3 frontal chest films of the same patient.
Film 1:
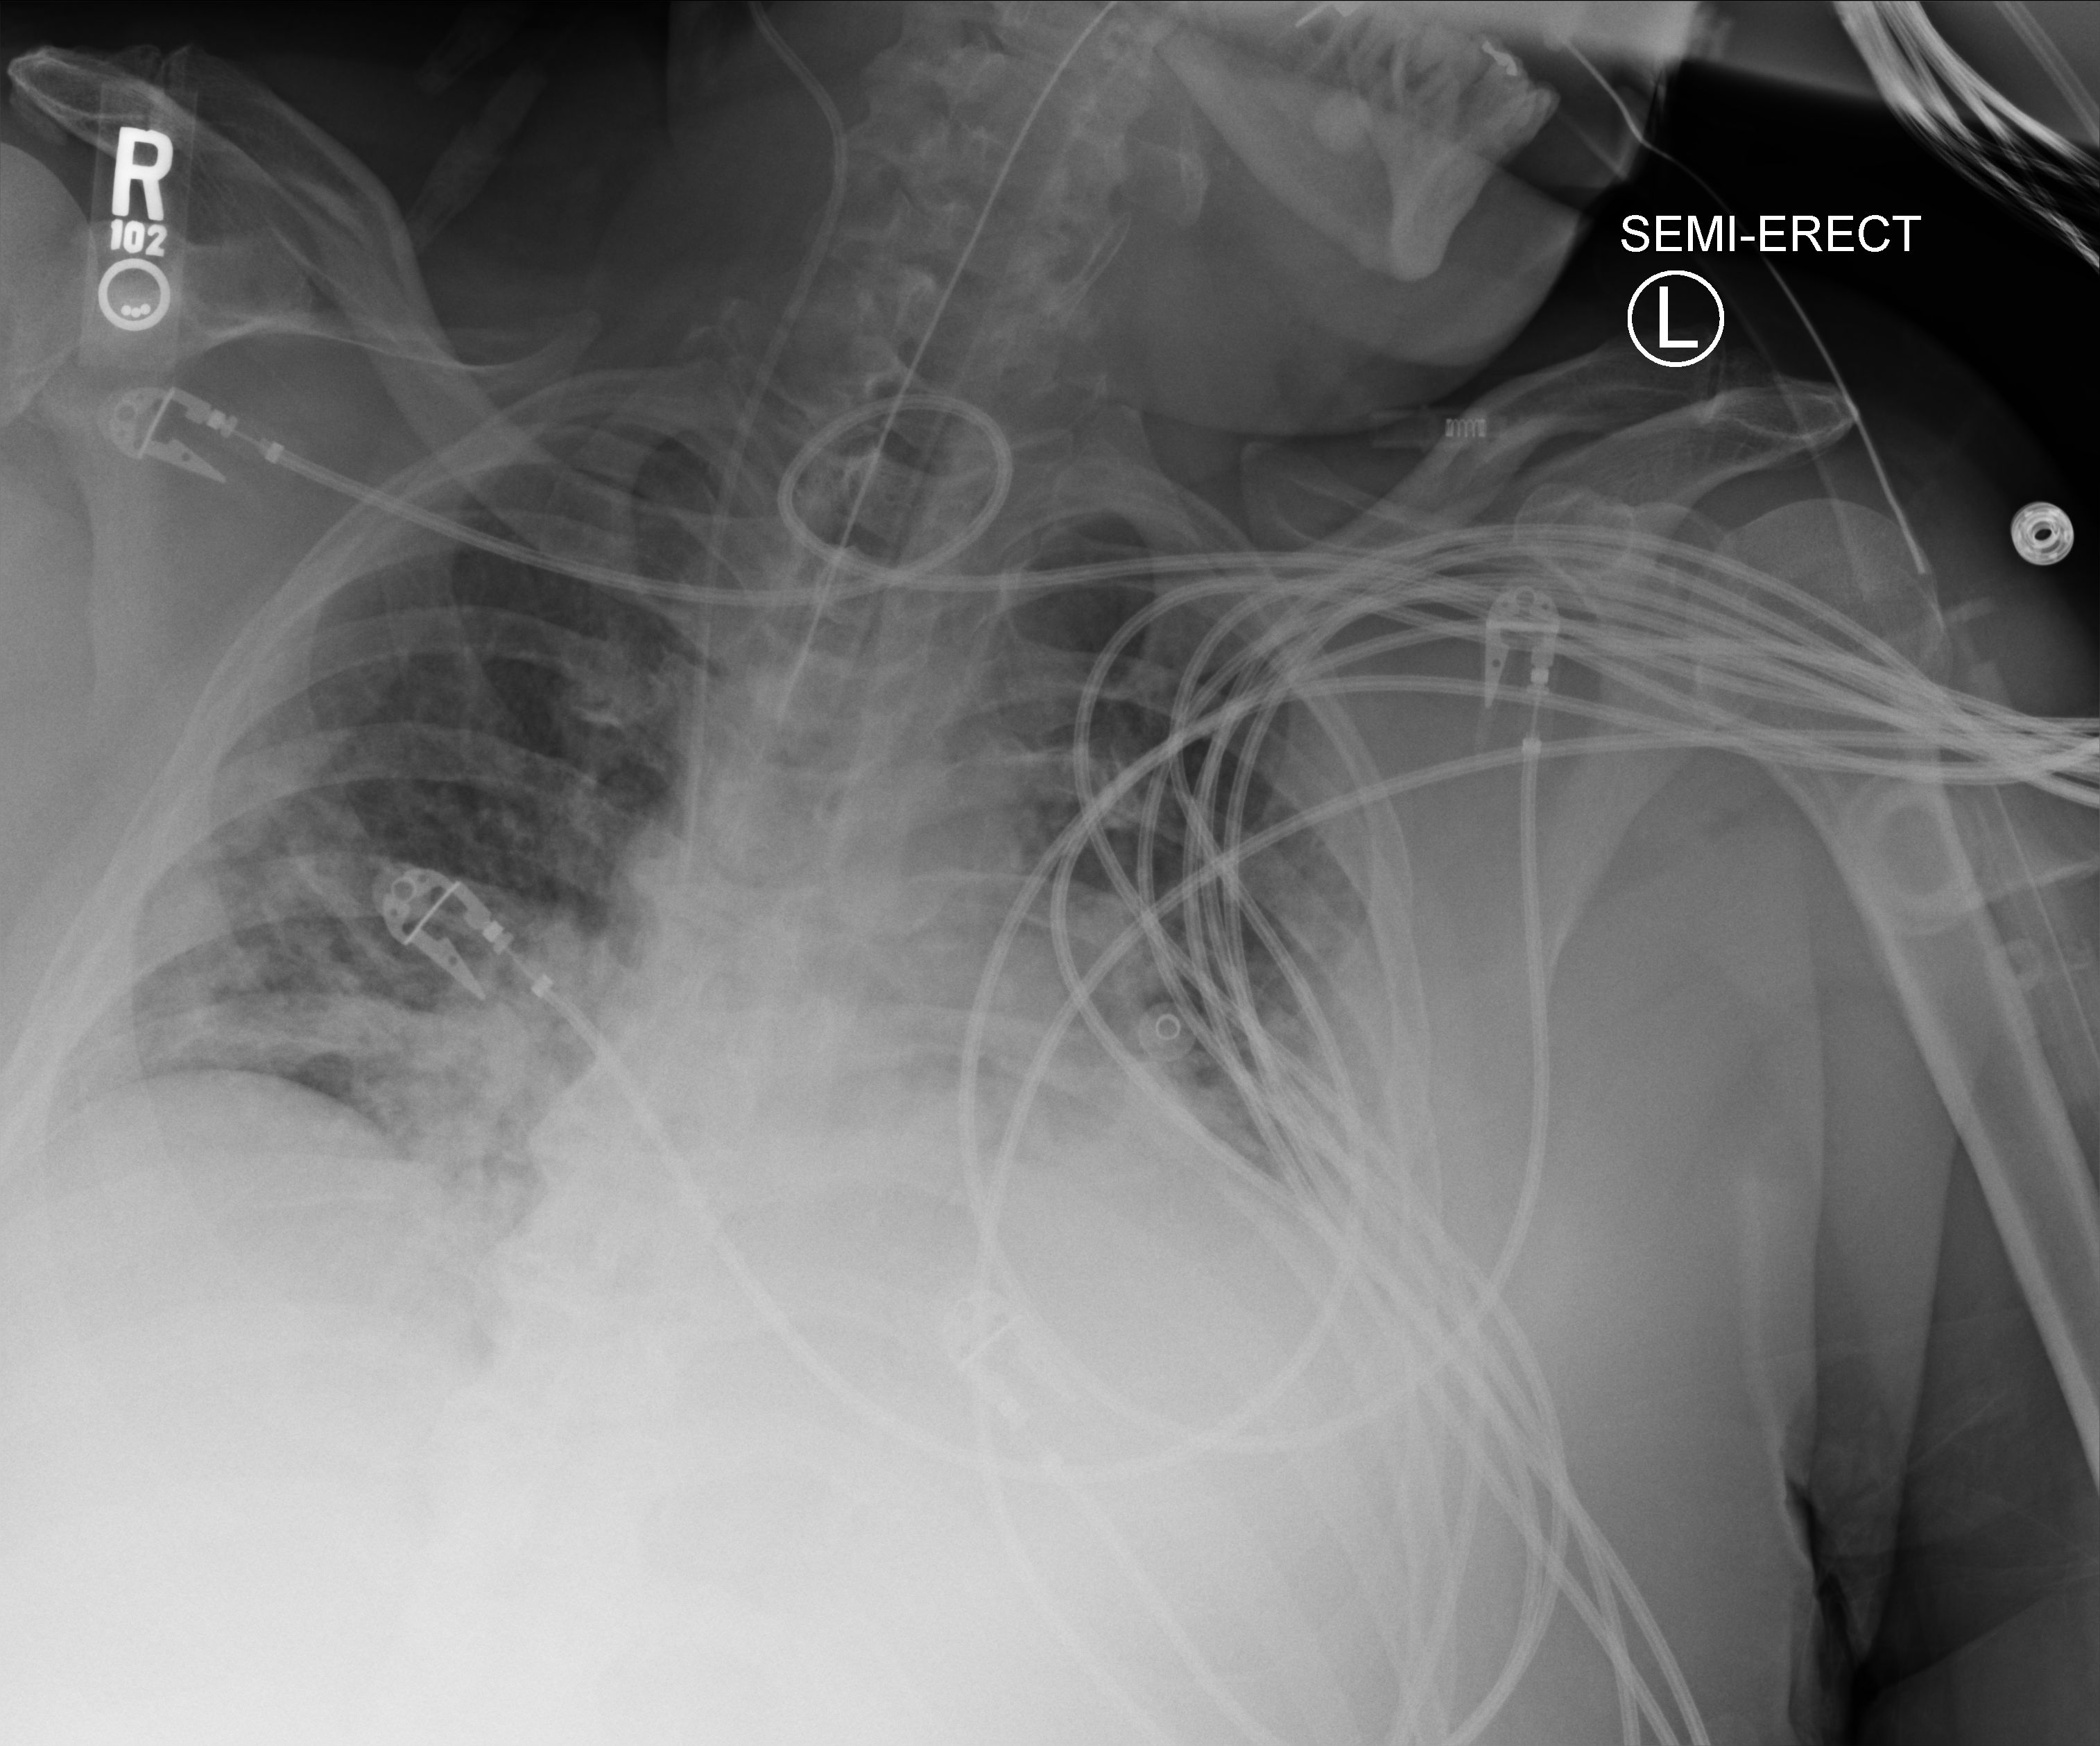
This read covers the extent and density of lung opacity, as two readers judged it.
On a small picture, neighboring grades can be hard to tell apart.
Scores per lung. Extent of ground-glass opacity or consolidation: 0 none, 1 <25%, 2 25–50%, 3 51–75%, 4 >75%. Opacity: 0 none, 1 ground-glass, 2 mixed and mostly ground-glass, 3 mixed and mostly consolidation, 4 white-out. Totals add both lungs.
Reader 1: extent right 2, left 2 (total 4); opacity right 3, left 3 (total 6).
Reader 2: extent right 2, left 2 (total 4); opacity right 2, left 2 (total 4).
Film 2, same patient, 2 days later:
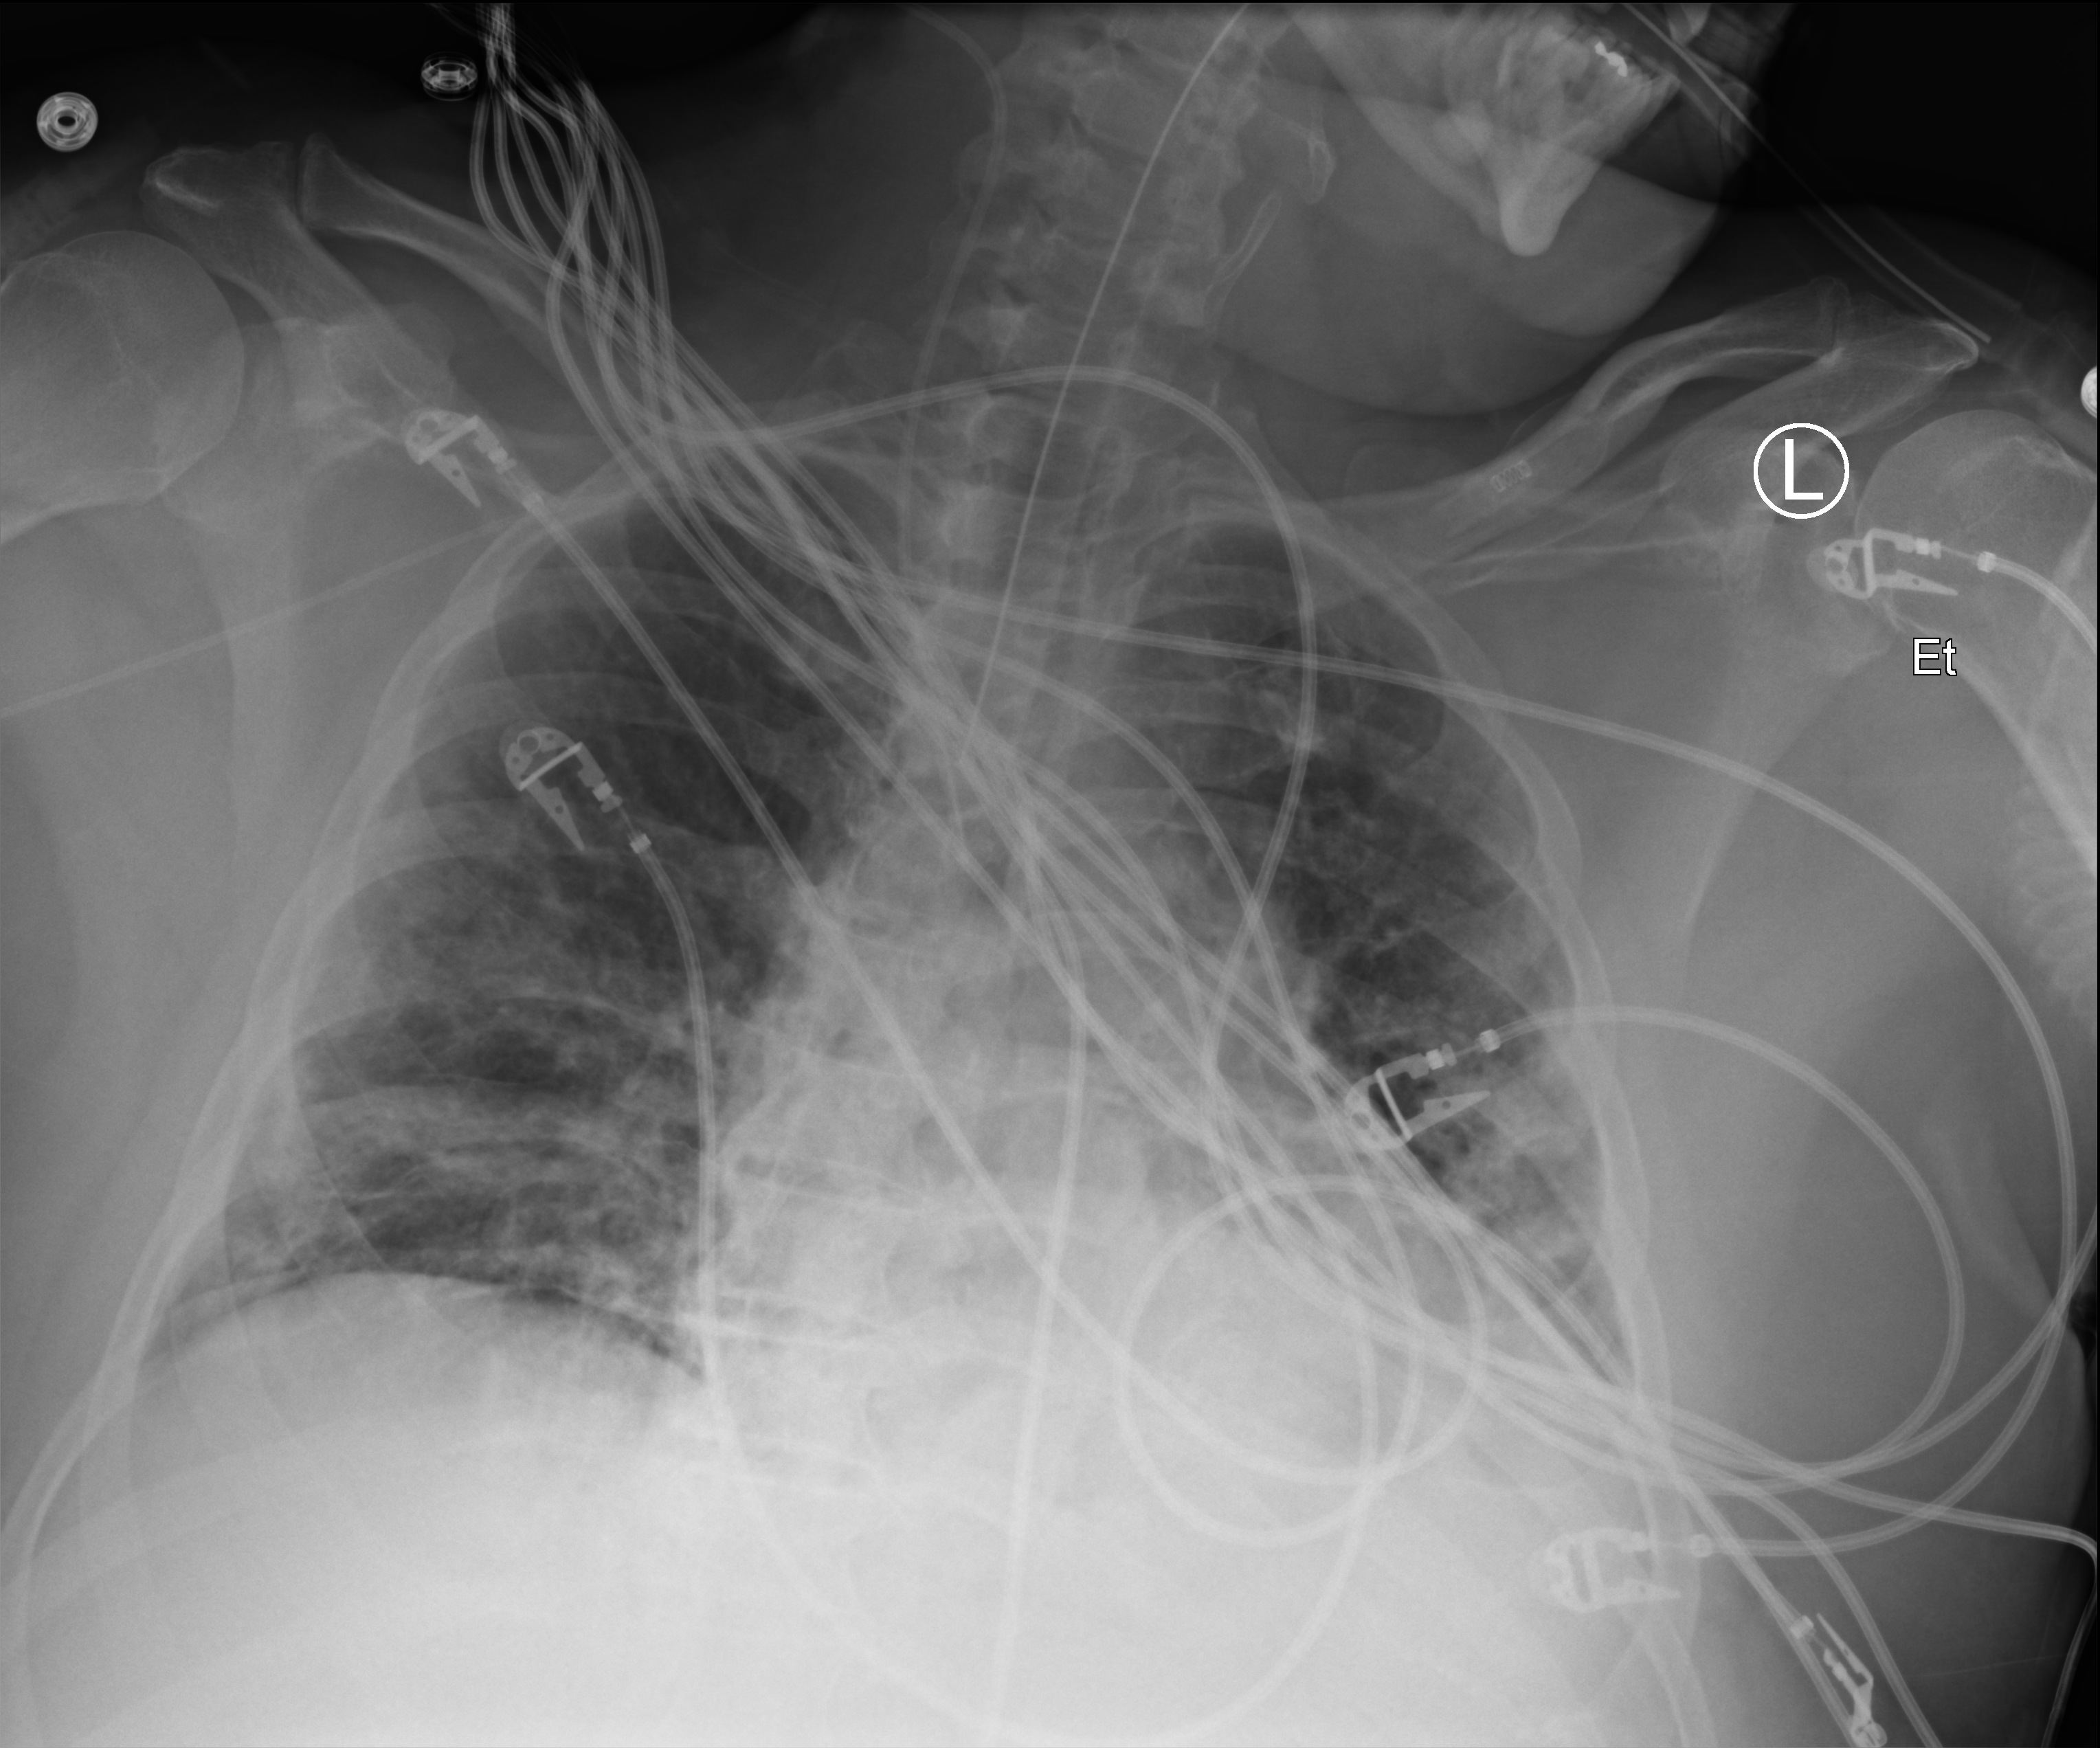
Reader 1: extent right 2, left 2 (total 4); opacity right 3, left 3 (total 6).
Reader 2: extent right 2, left 2 (total 4); opacity right 2, left 2 (total 4).
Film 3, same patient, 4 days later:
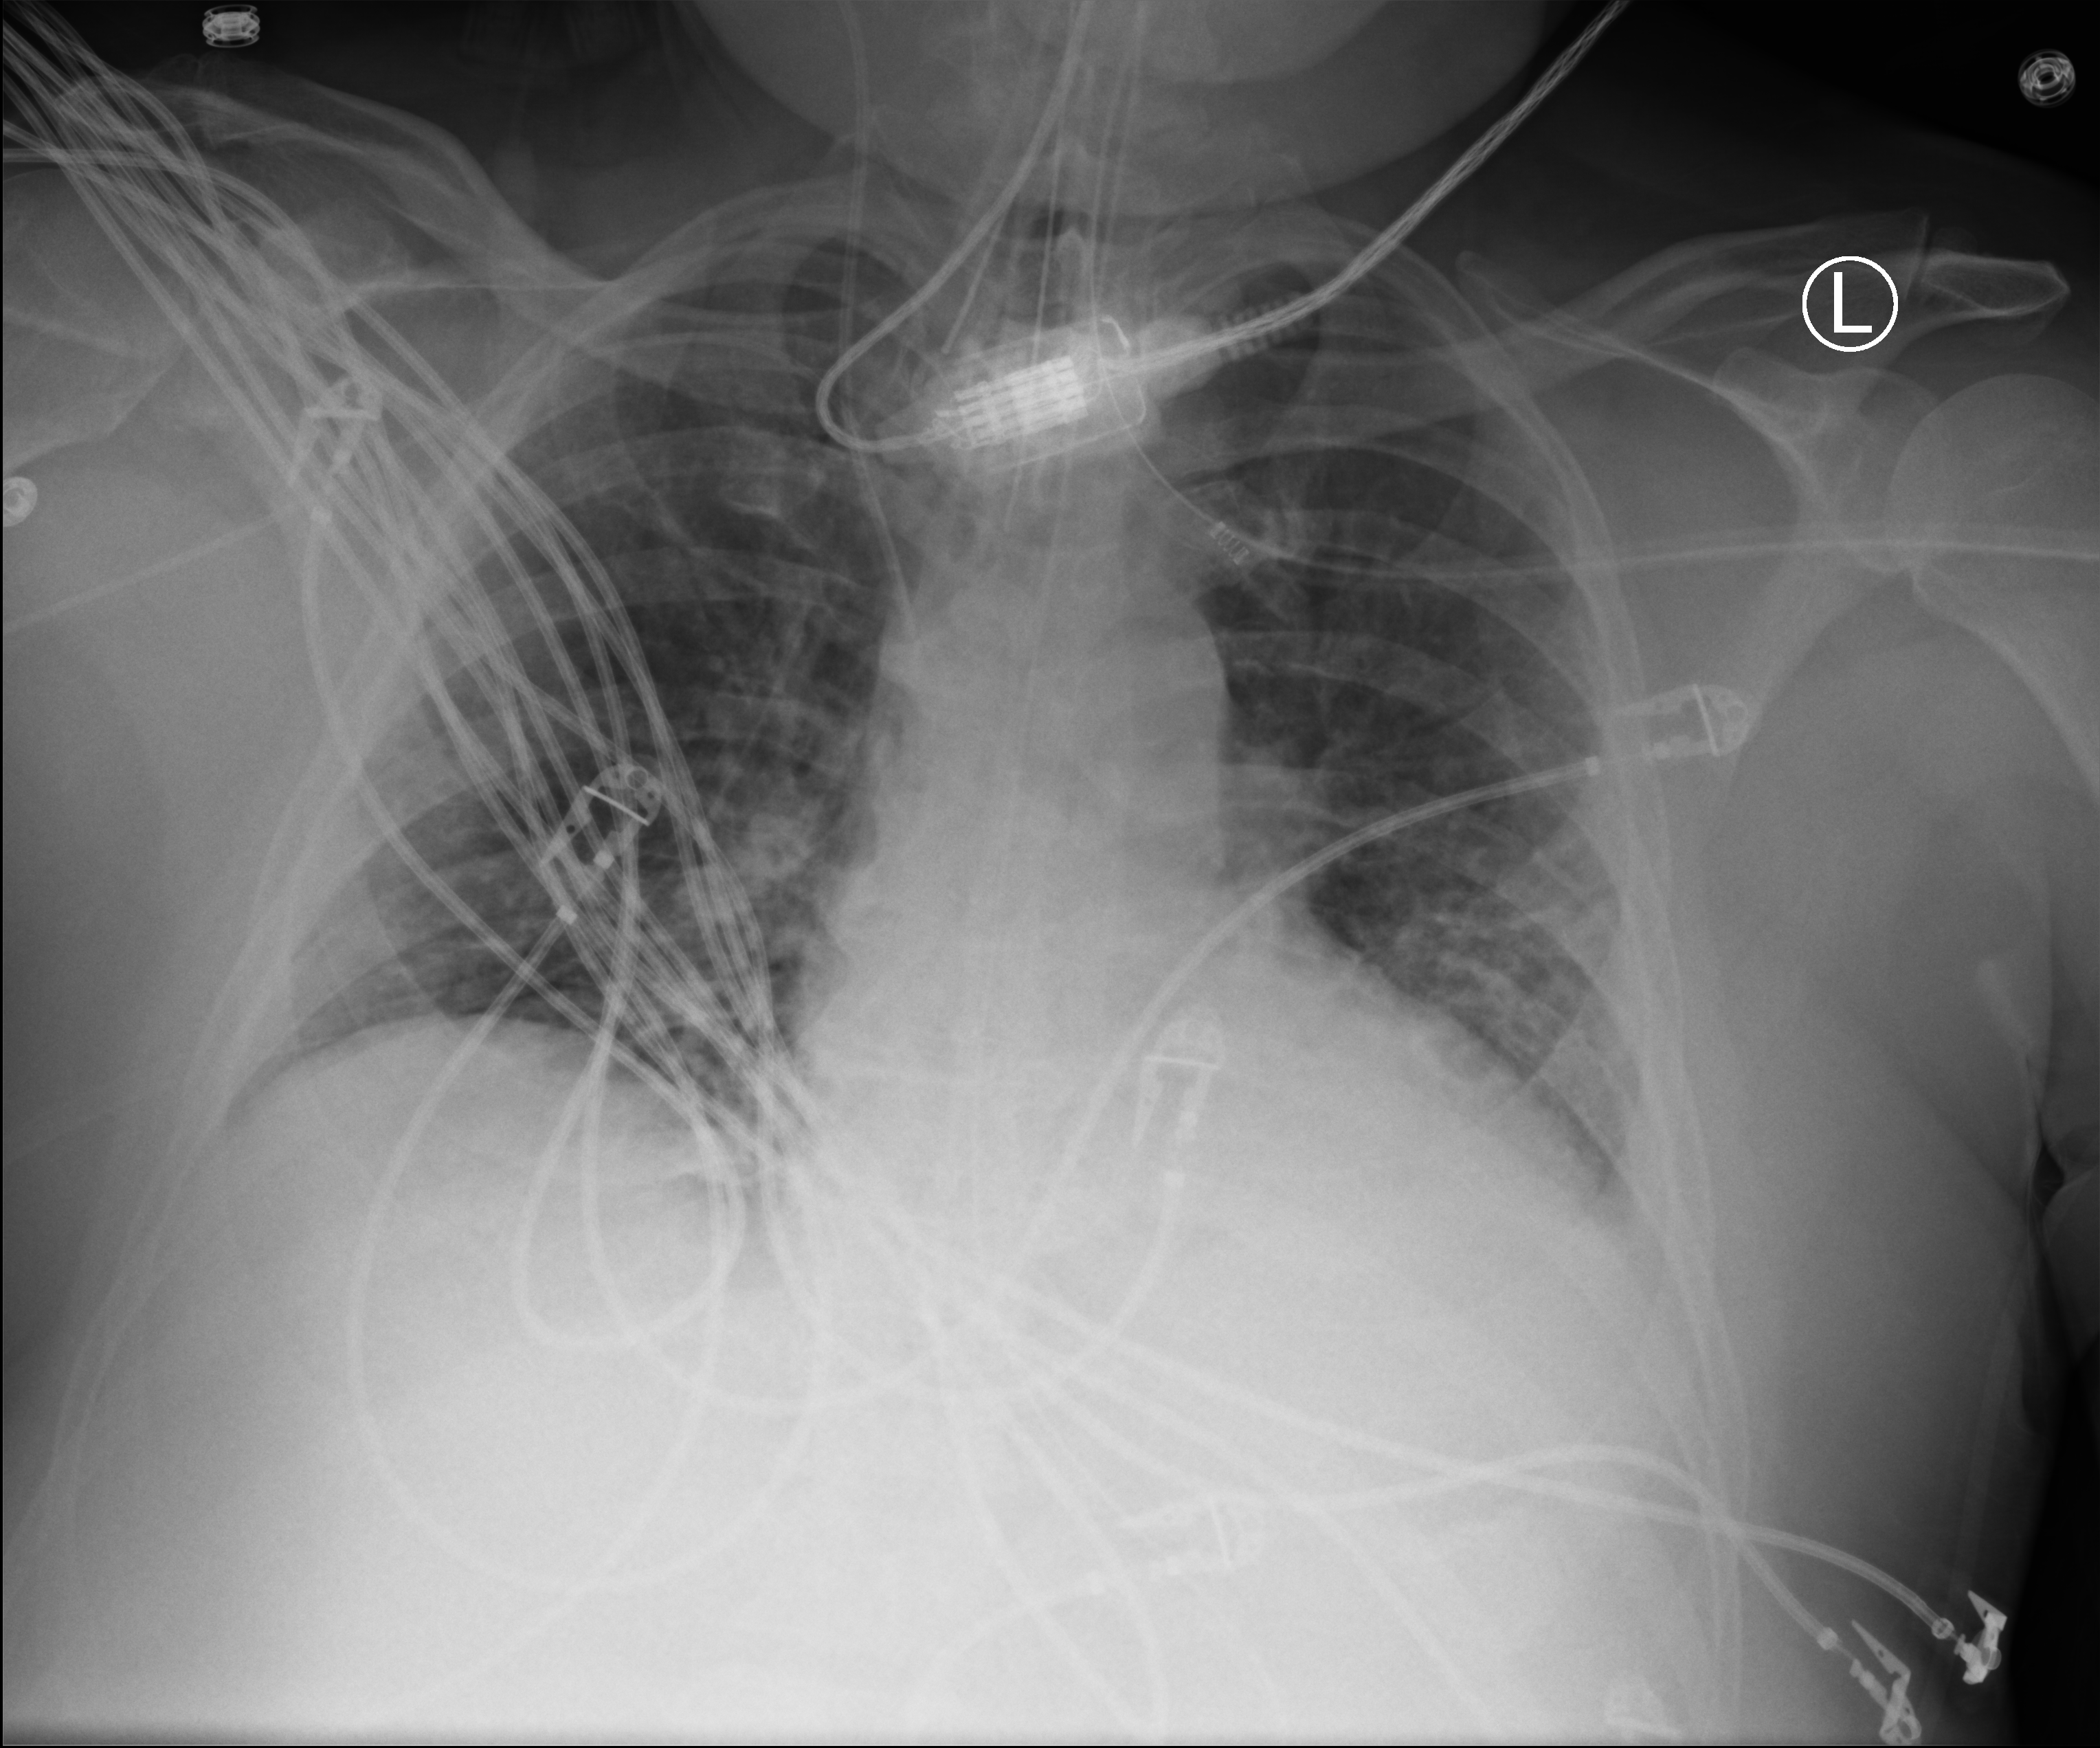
Reader 1: extent right 1, left 2 (total 3); opacity right 1, left 1 (total 2).
Reader 2: extent right 1, left 1 (total 2); opacity right 1, left 1 (total 2).
From the first film to the last, mean total extent fell from 4 to 2.5 of 8.